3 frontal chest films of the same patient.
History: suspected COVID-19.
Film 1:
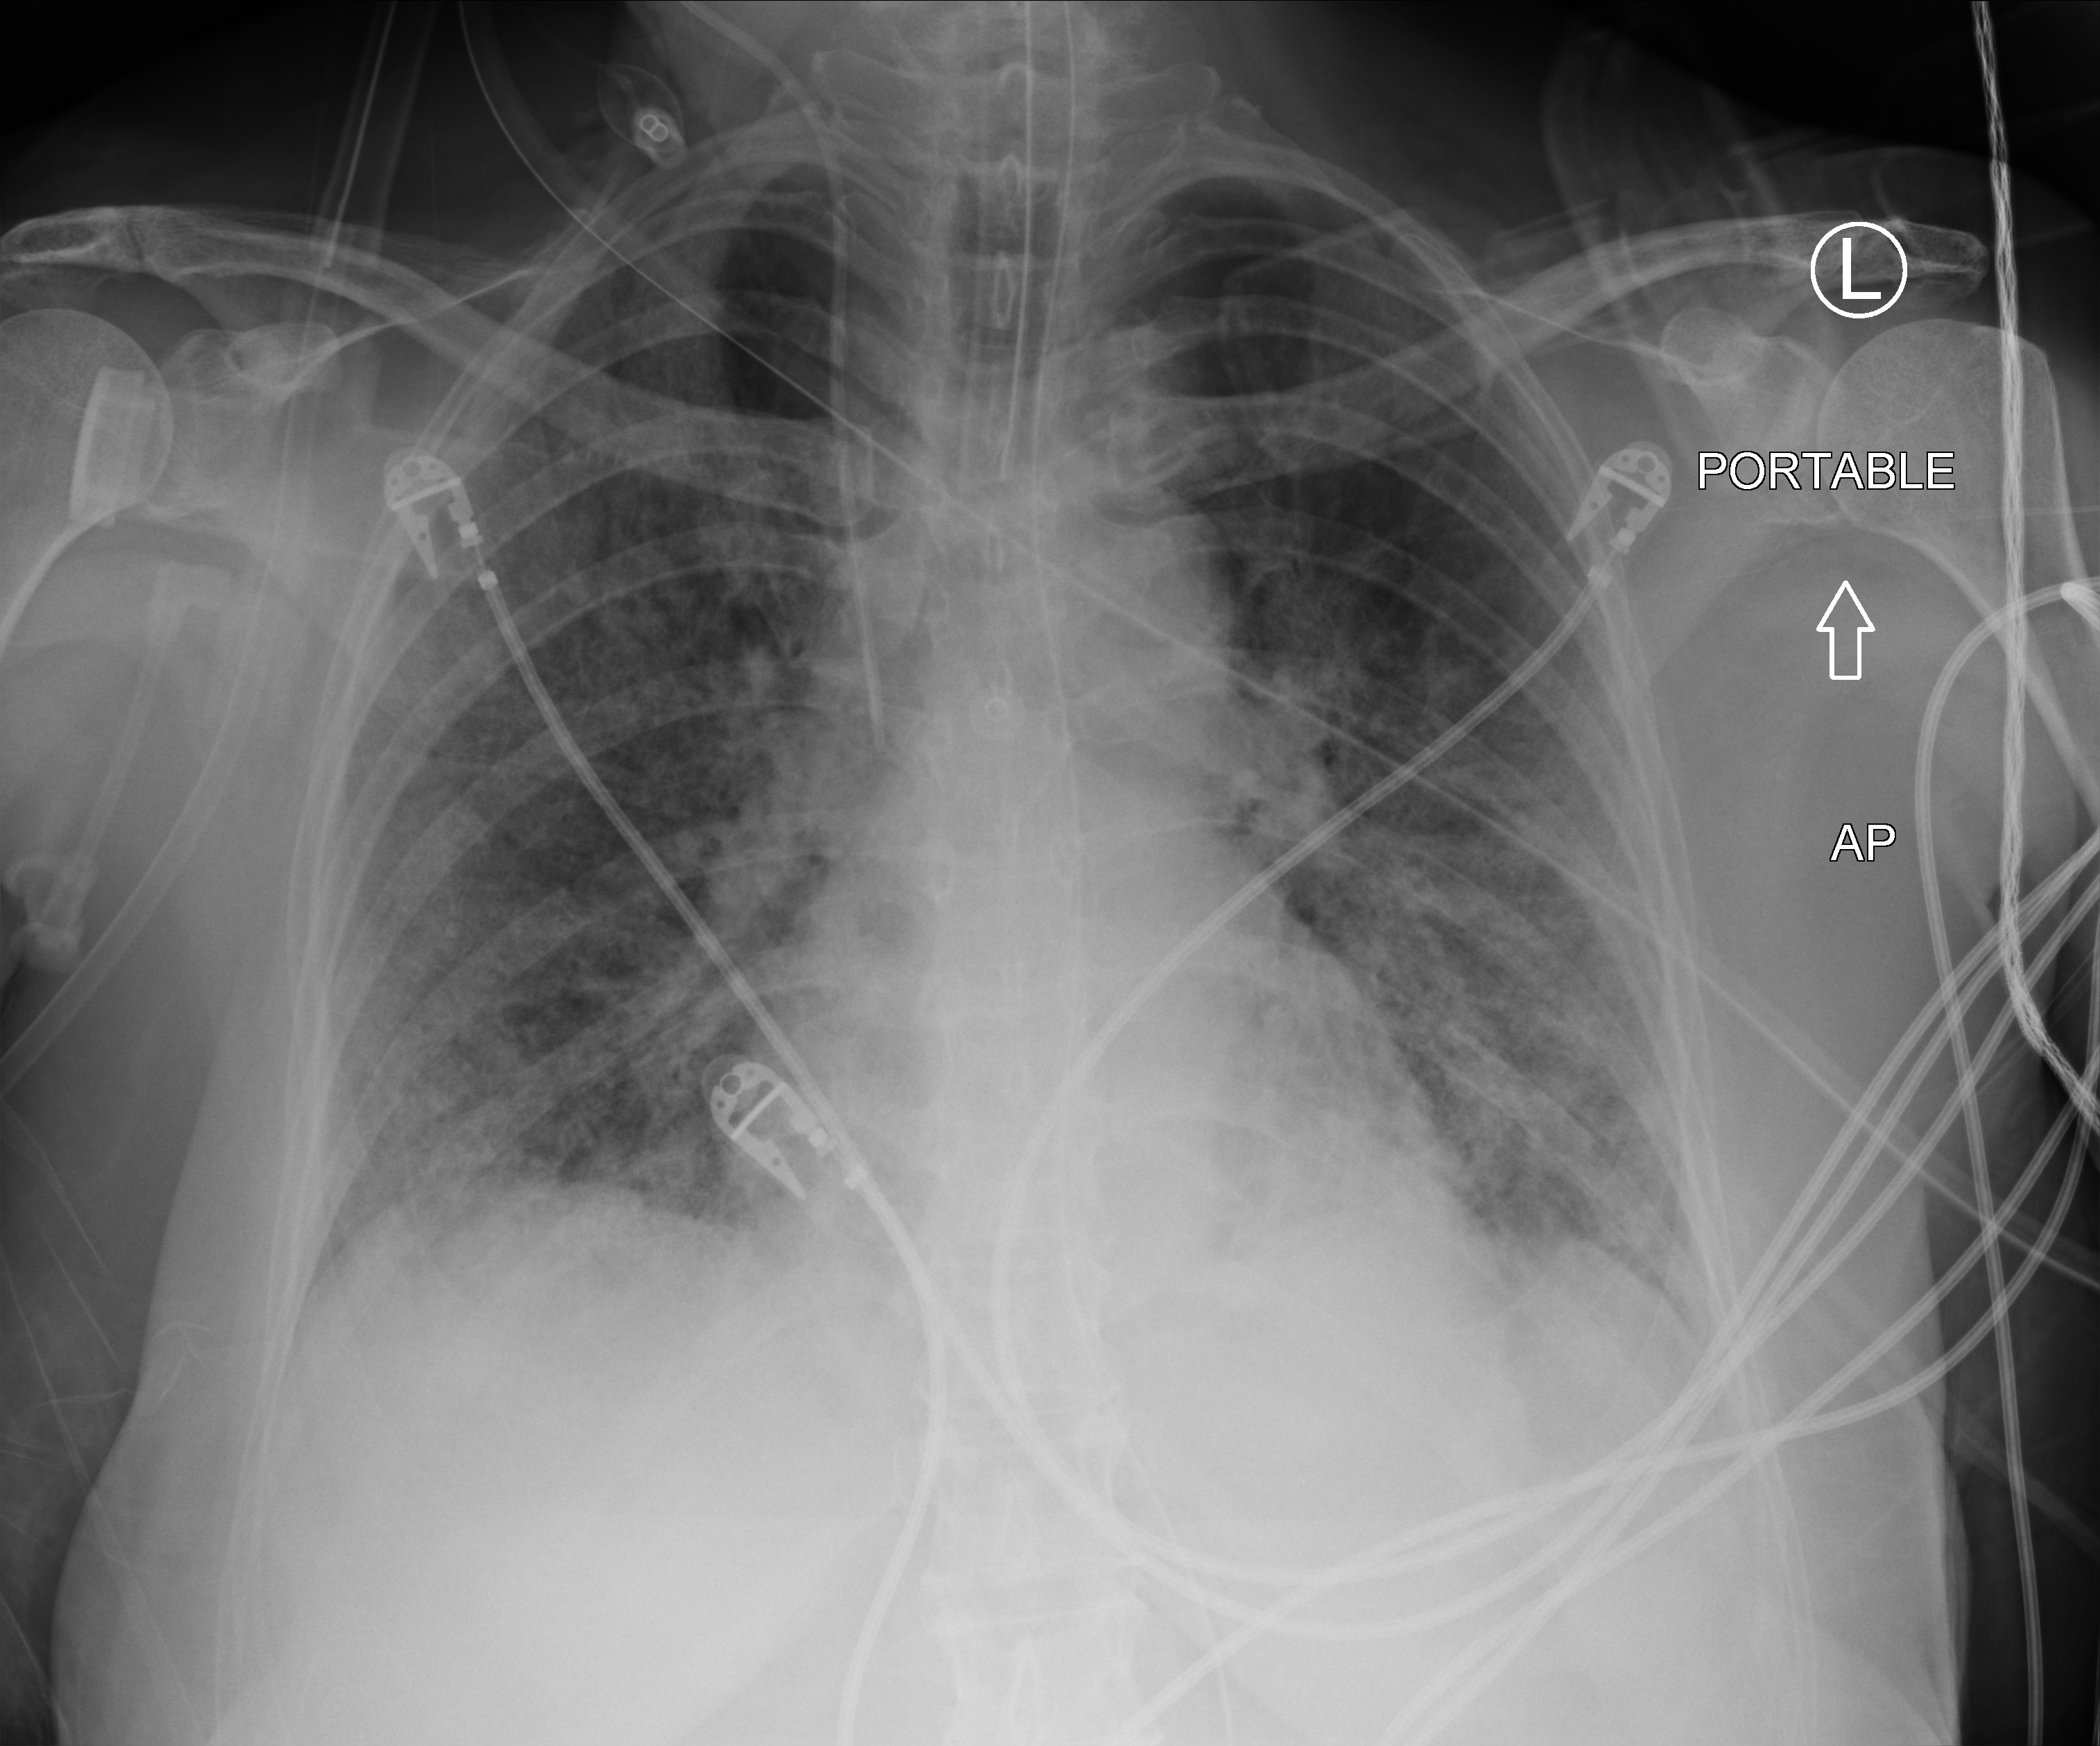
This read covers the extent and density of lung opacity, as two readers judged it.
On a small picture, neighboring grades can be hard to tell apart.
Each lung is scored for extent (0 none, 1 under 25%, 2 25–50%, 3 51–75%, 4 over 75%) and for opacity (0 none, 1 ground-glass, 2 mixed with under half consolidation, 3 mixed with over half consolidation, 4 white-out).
Reader 1: extent right 3, left 2 (total 5); opacity right 1, left 1 (total 2).
Reader 2: extent right 4, left 2 (total 6); opacity right 2, left 2 (total 4).
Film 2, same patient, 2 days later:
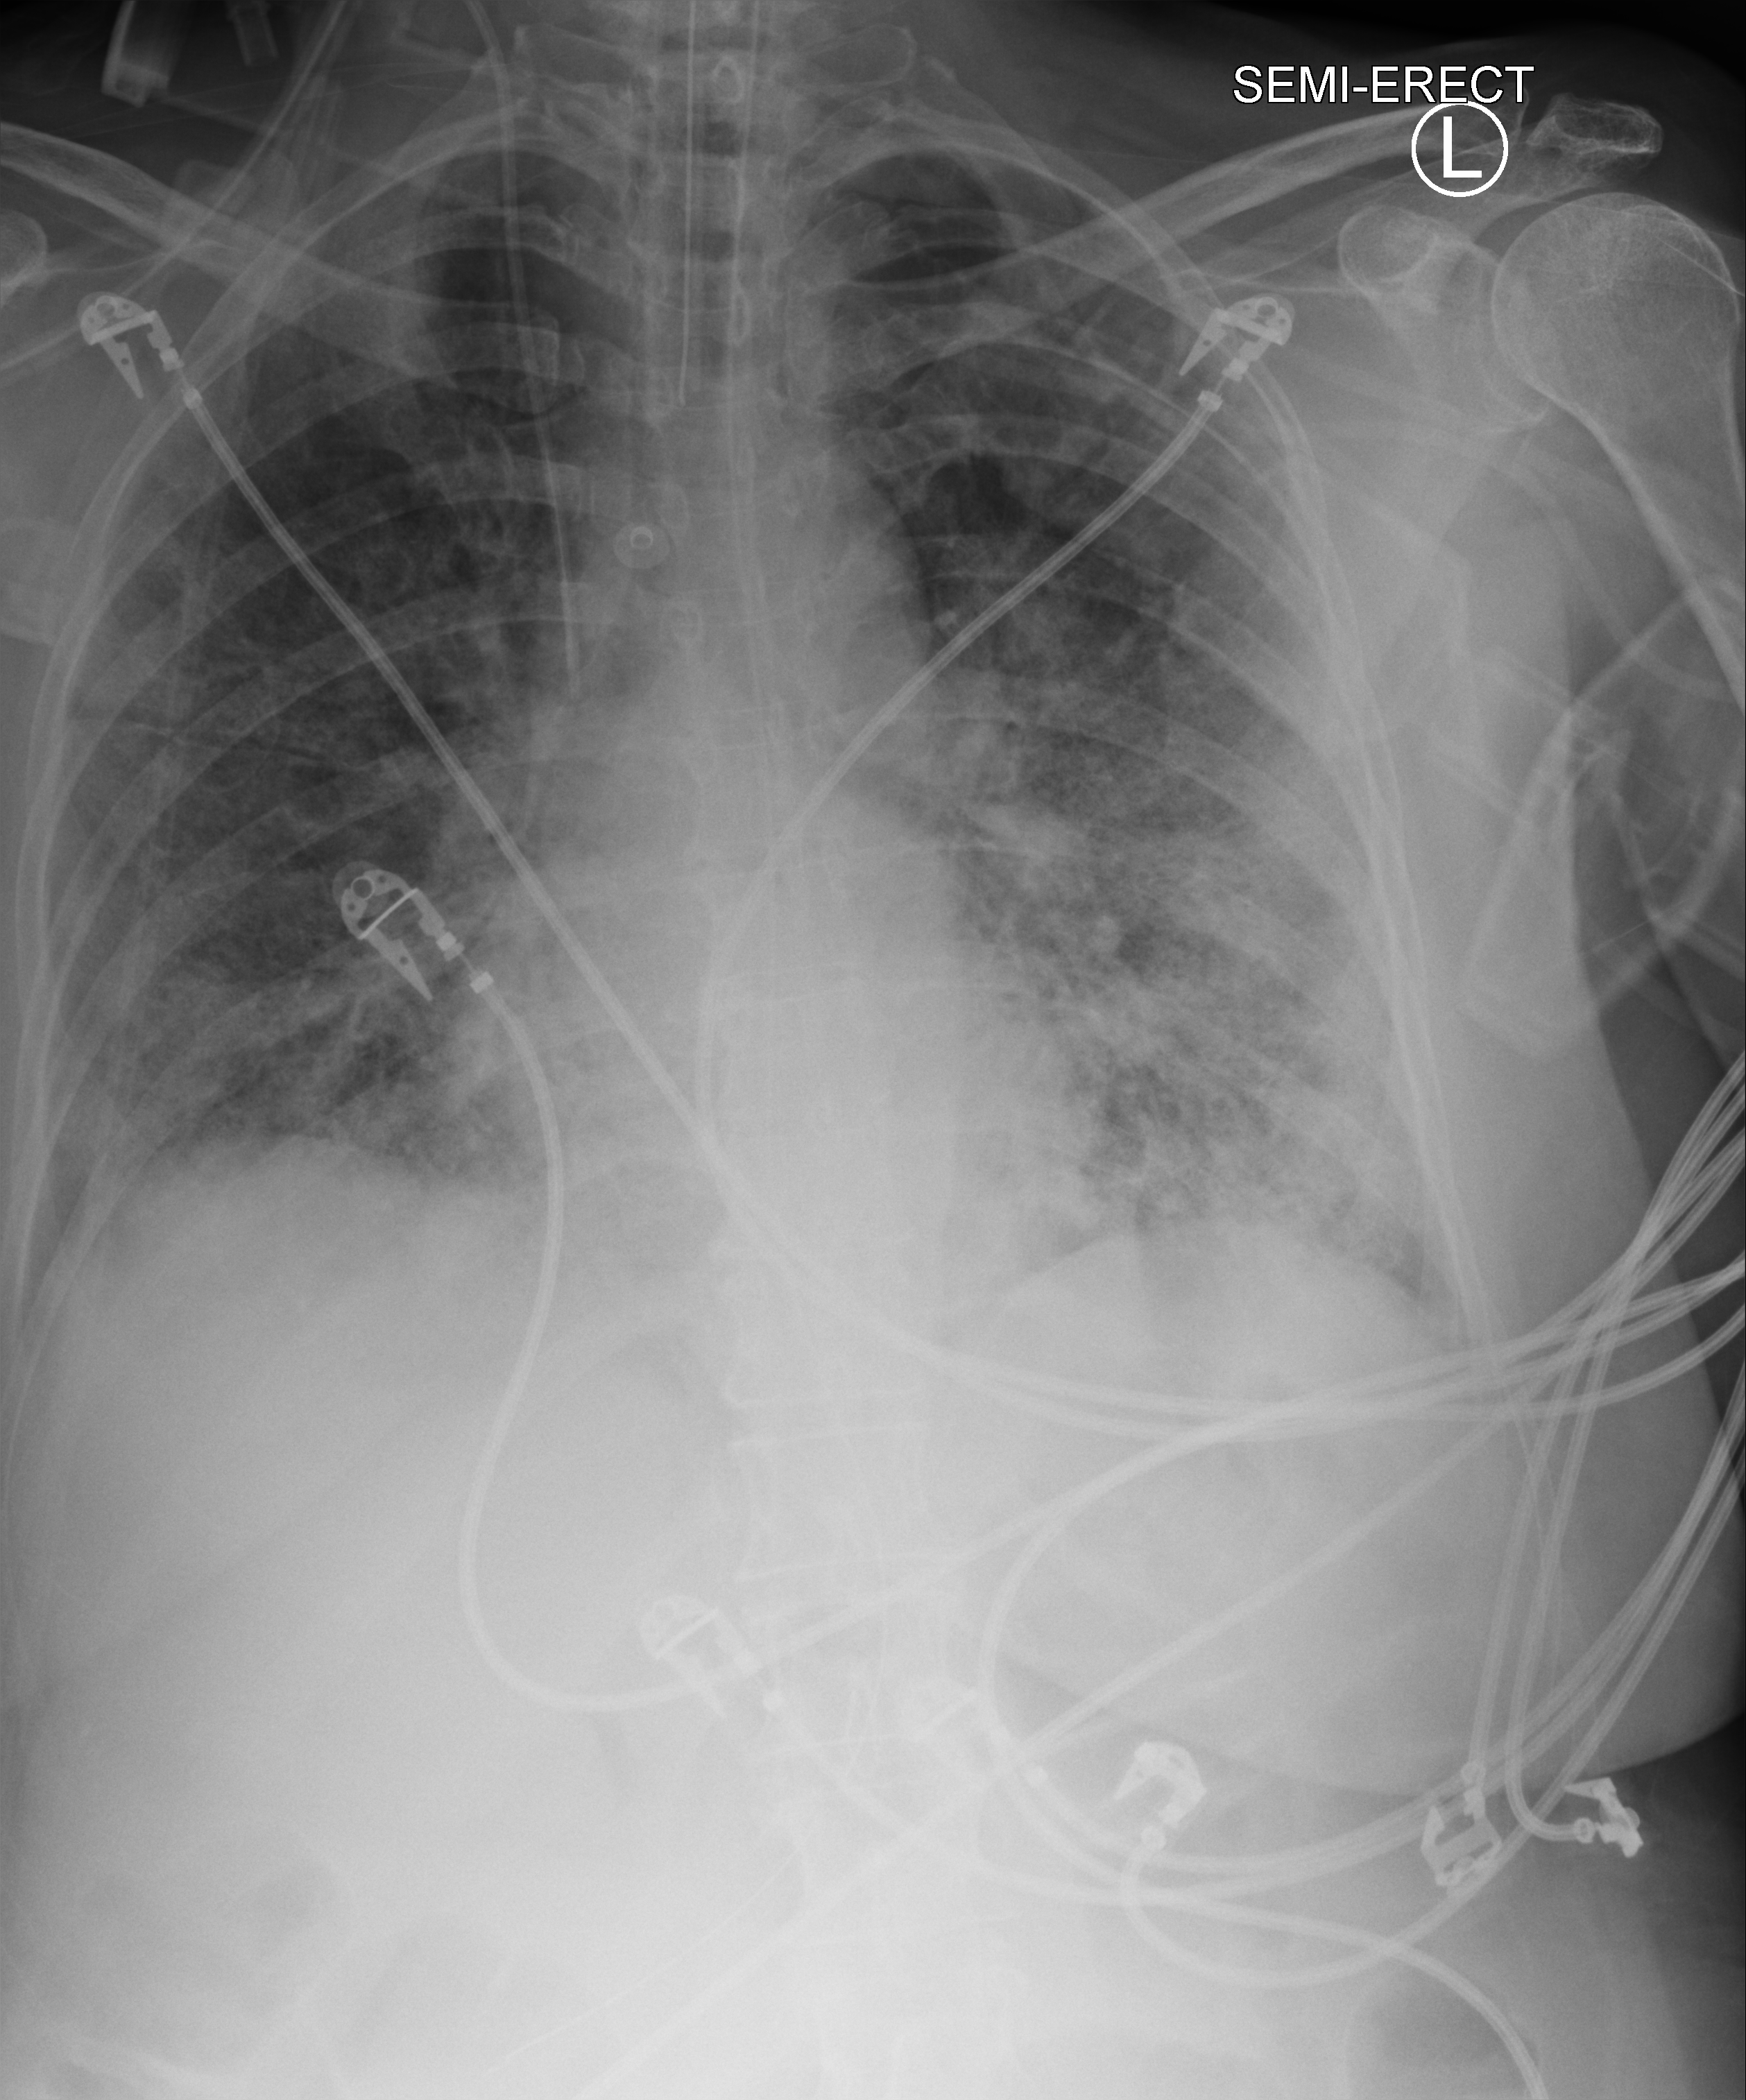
Reader 1: extent right 3, left 3 (total 6); opacity right 1, left 3 (total 4).
Reader 2: extent right 3, left 3 (total 6); opacity right 2, left 3 (total 5).
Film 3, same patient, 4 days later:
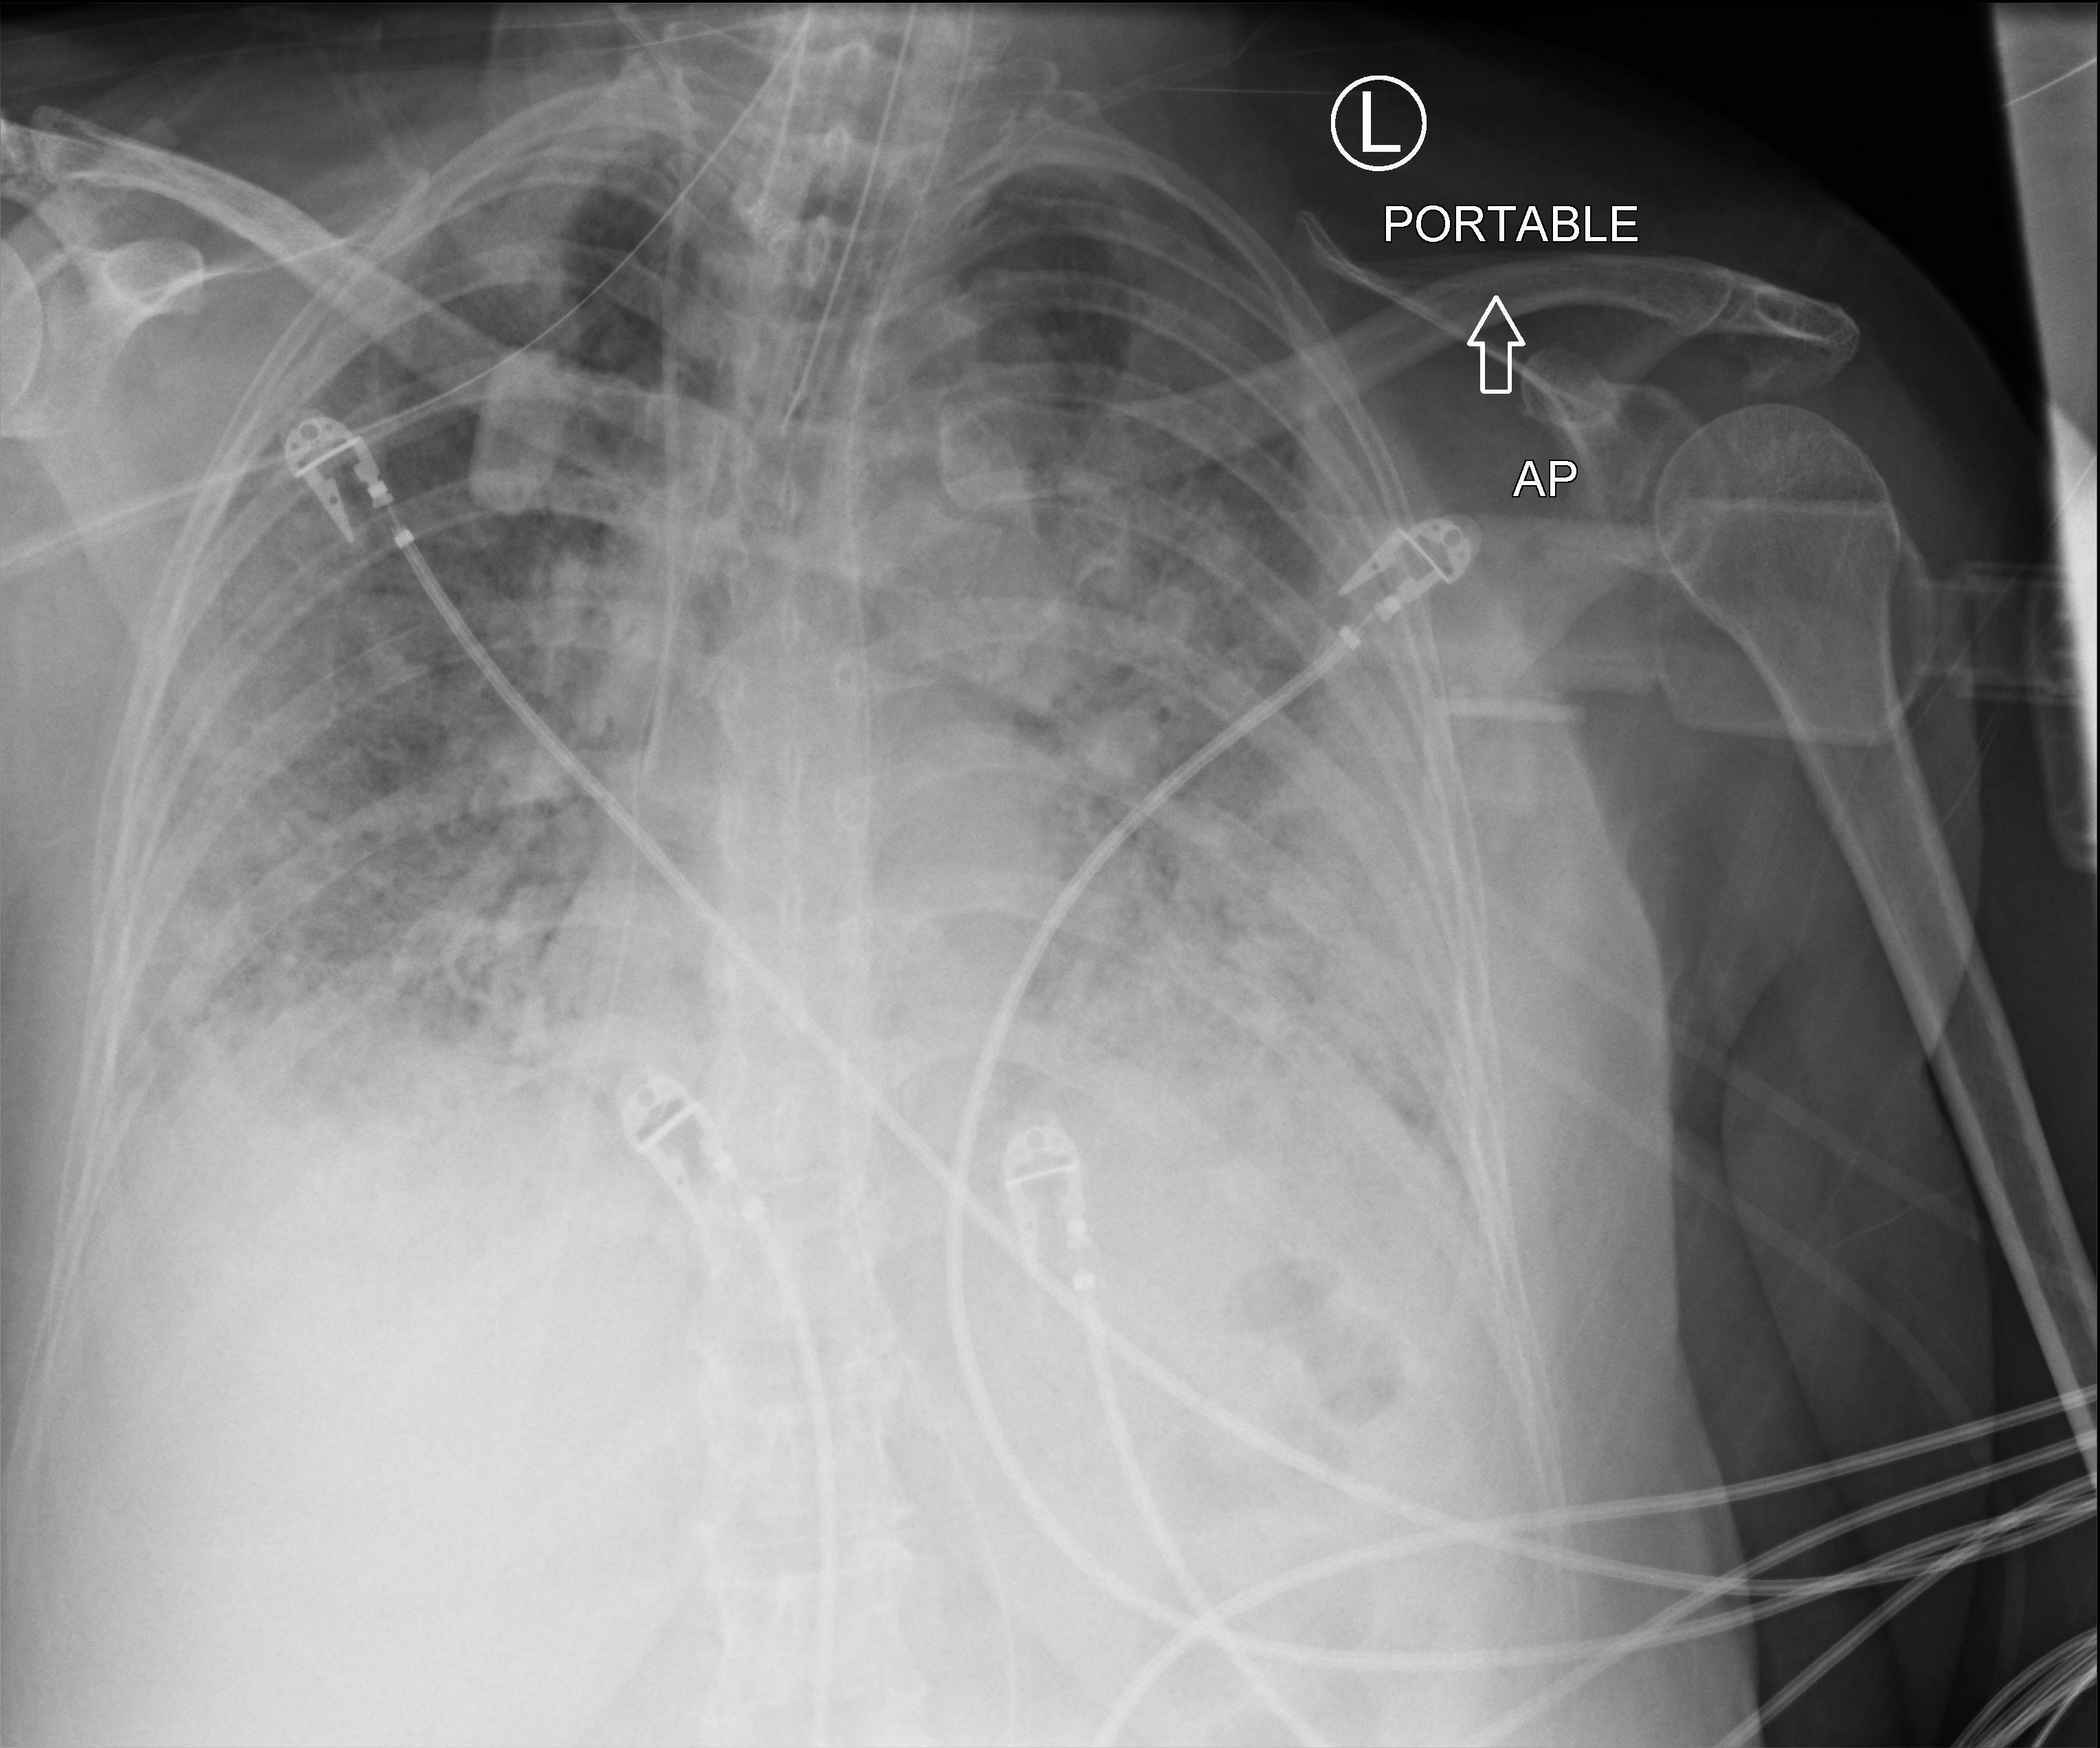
Reader 1: extent right 3, left 3 (total 6); opacity right 2, left 3 (total 5).
Reader 2: extent right 4, left 4 (total 8); opacity right 3, left 3 (total 6).
From the first film to the last, mean total extent rose from 5.5 to 7 of 8.